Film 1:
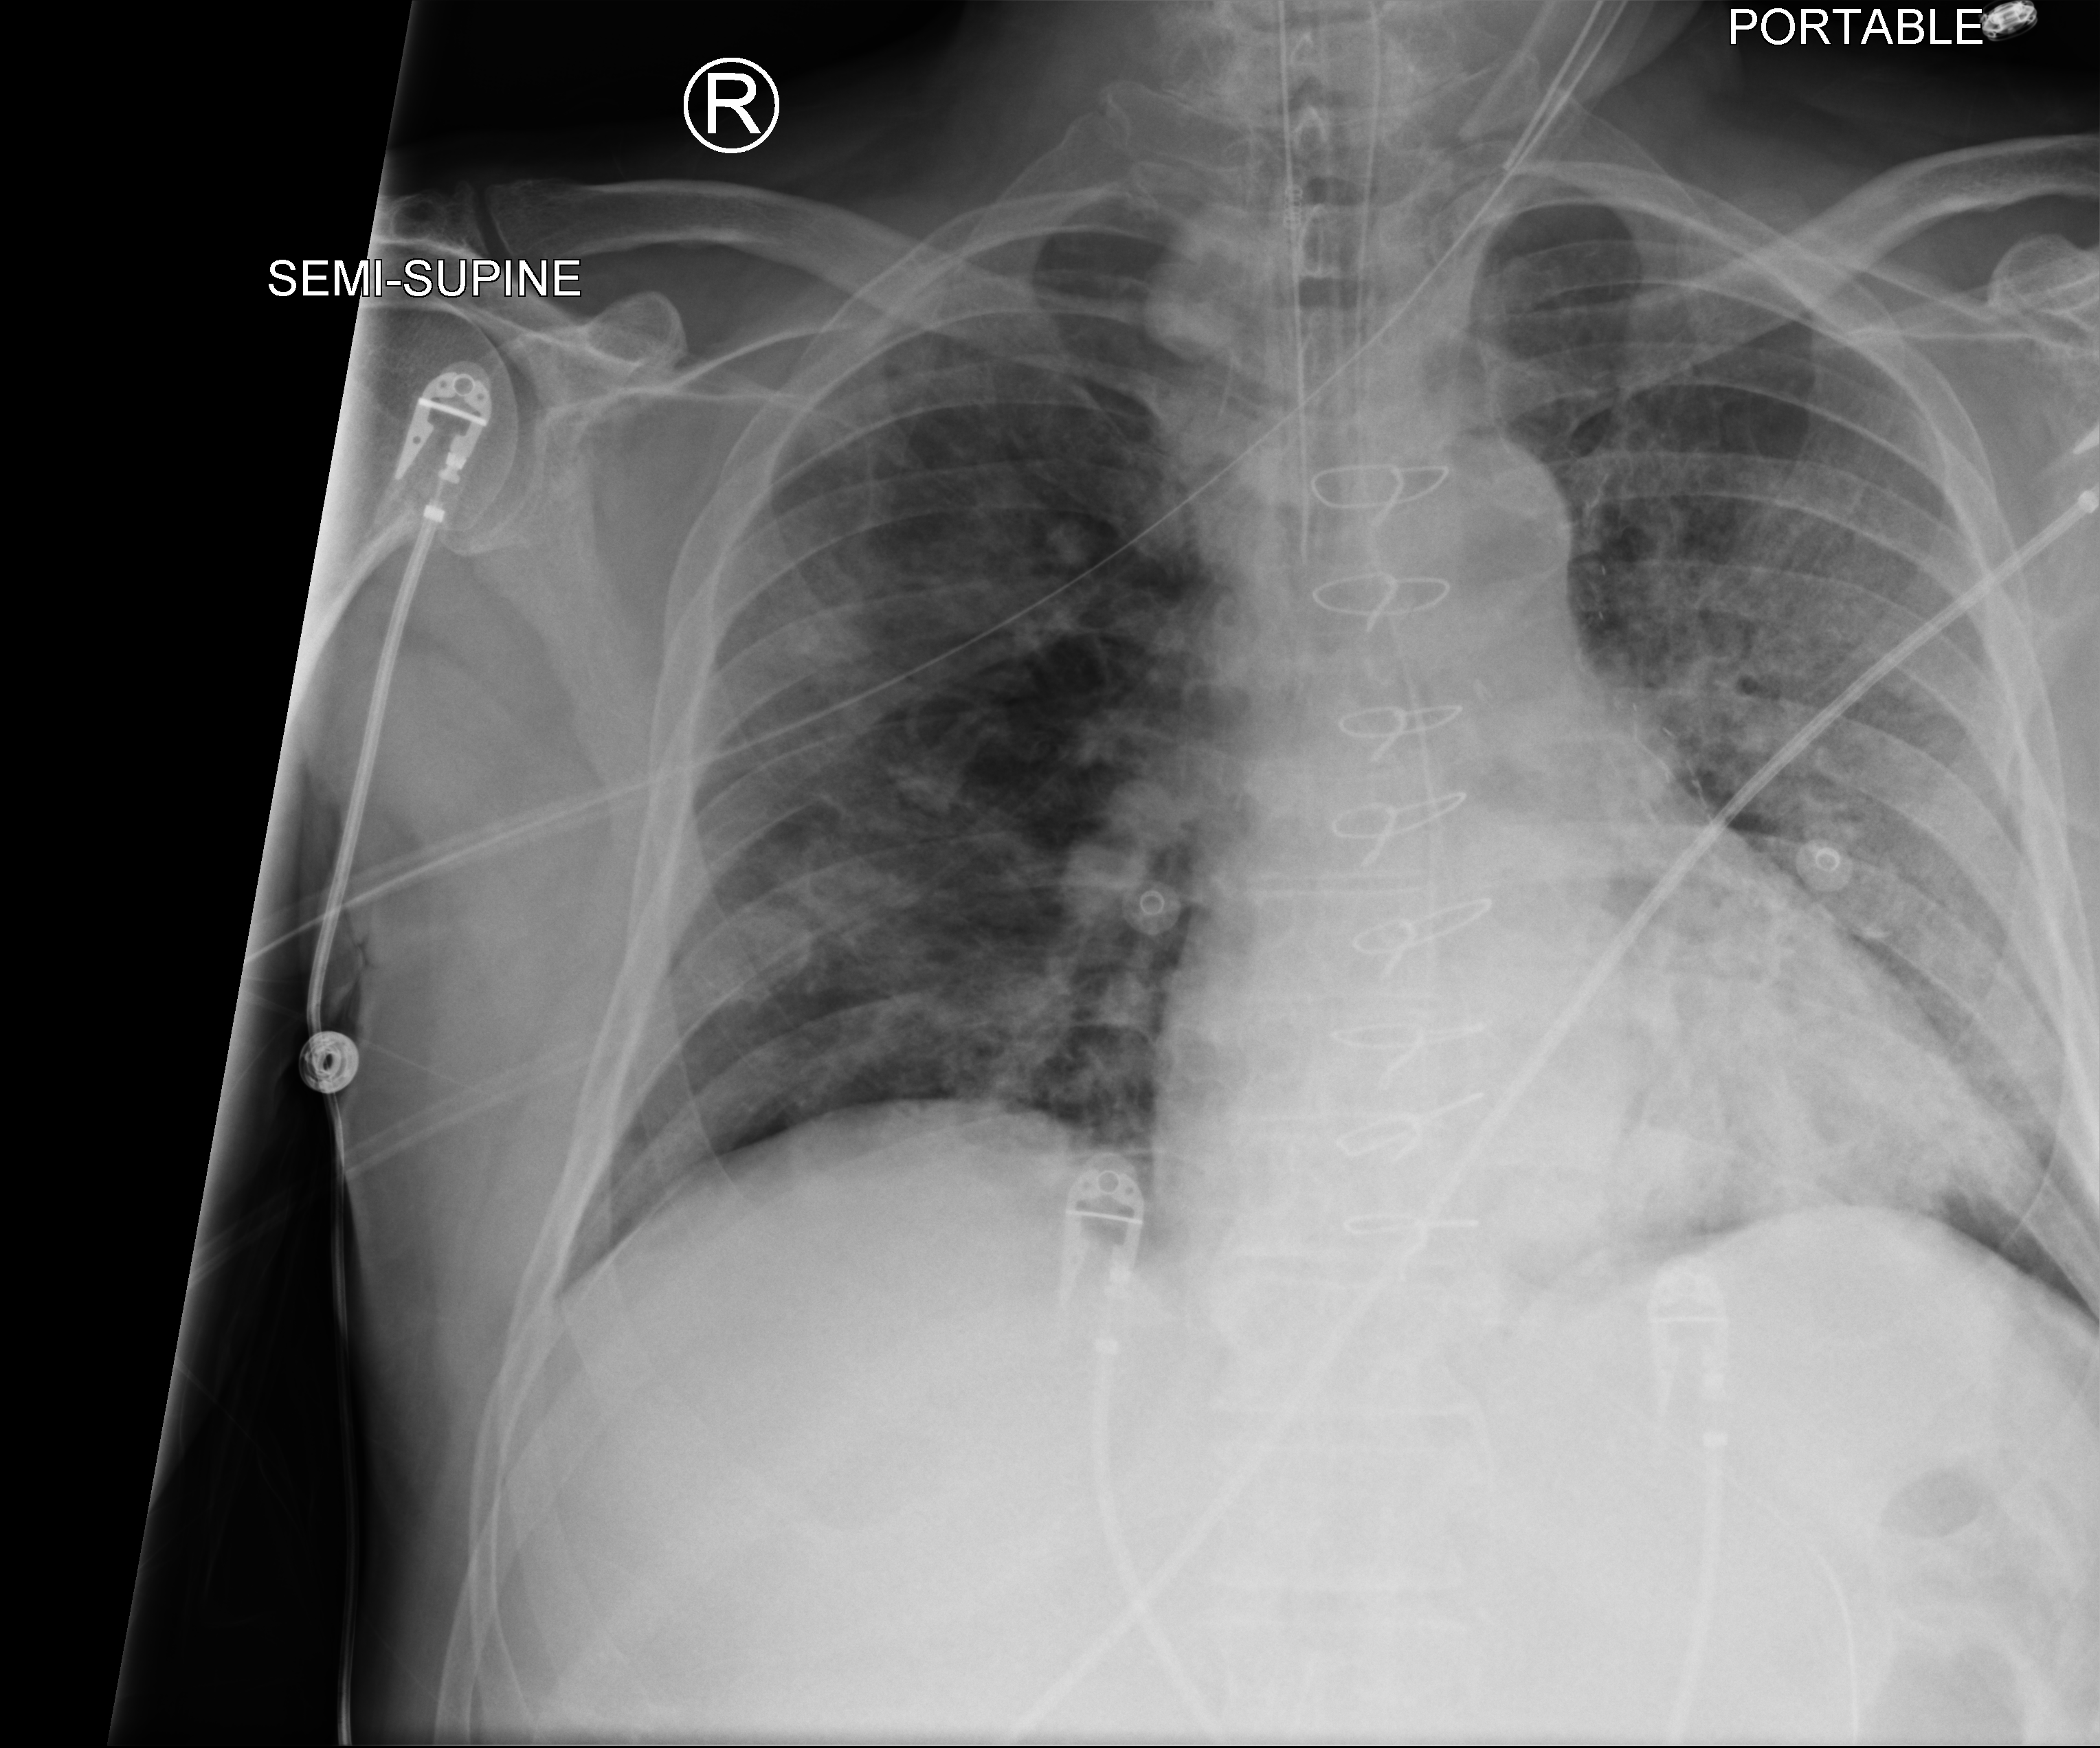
Frontal chest film.
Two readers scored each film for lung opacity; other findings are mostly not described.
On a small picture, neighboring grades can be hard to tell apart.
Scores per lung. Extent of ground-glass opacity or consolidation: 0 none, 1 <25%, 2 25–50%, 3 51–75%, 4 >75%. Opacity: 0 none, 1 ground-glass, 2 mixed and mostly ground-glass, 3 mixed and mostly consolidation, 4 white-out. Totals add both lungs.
Reader 1: extent right 2, left 3 (total 5); opacity right 1, left 1 (total 2).
Reader 2: extent right 4, left 3 (total 7); opacity right 1, left 2 (total 3).
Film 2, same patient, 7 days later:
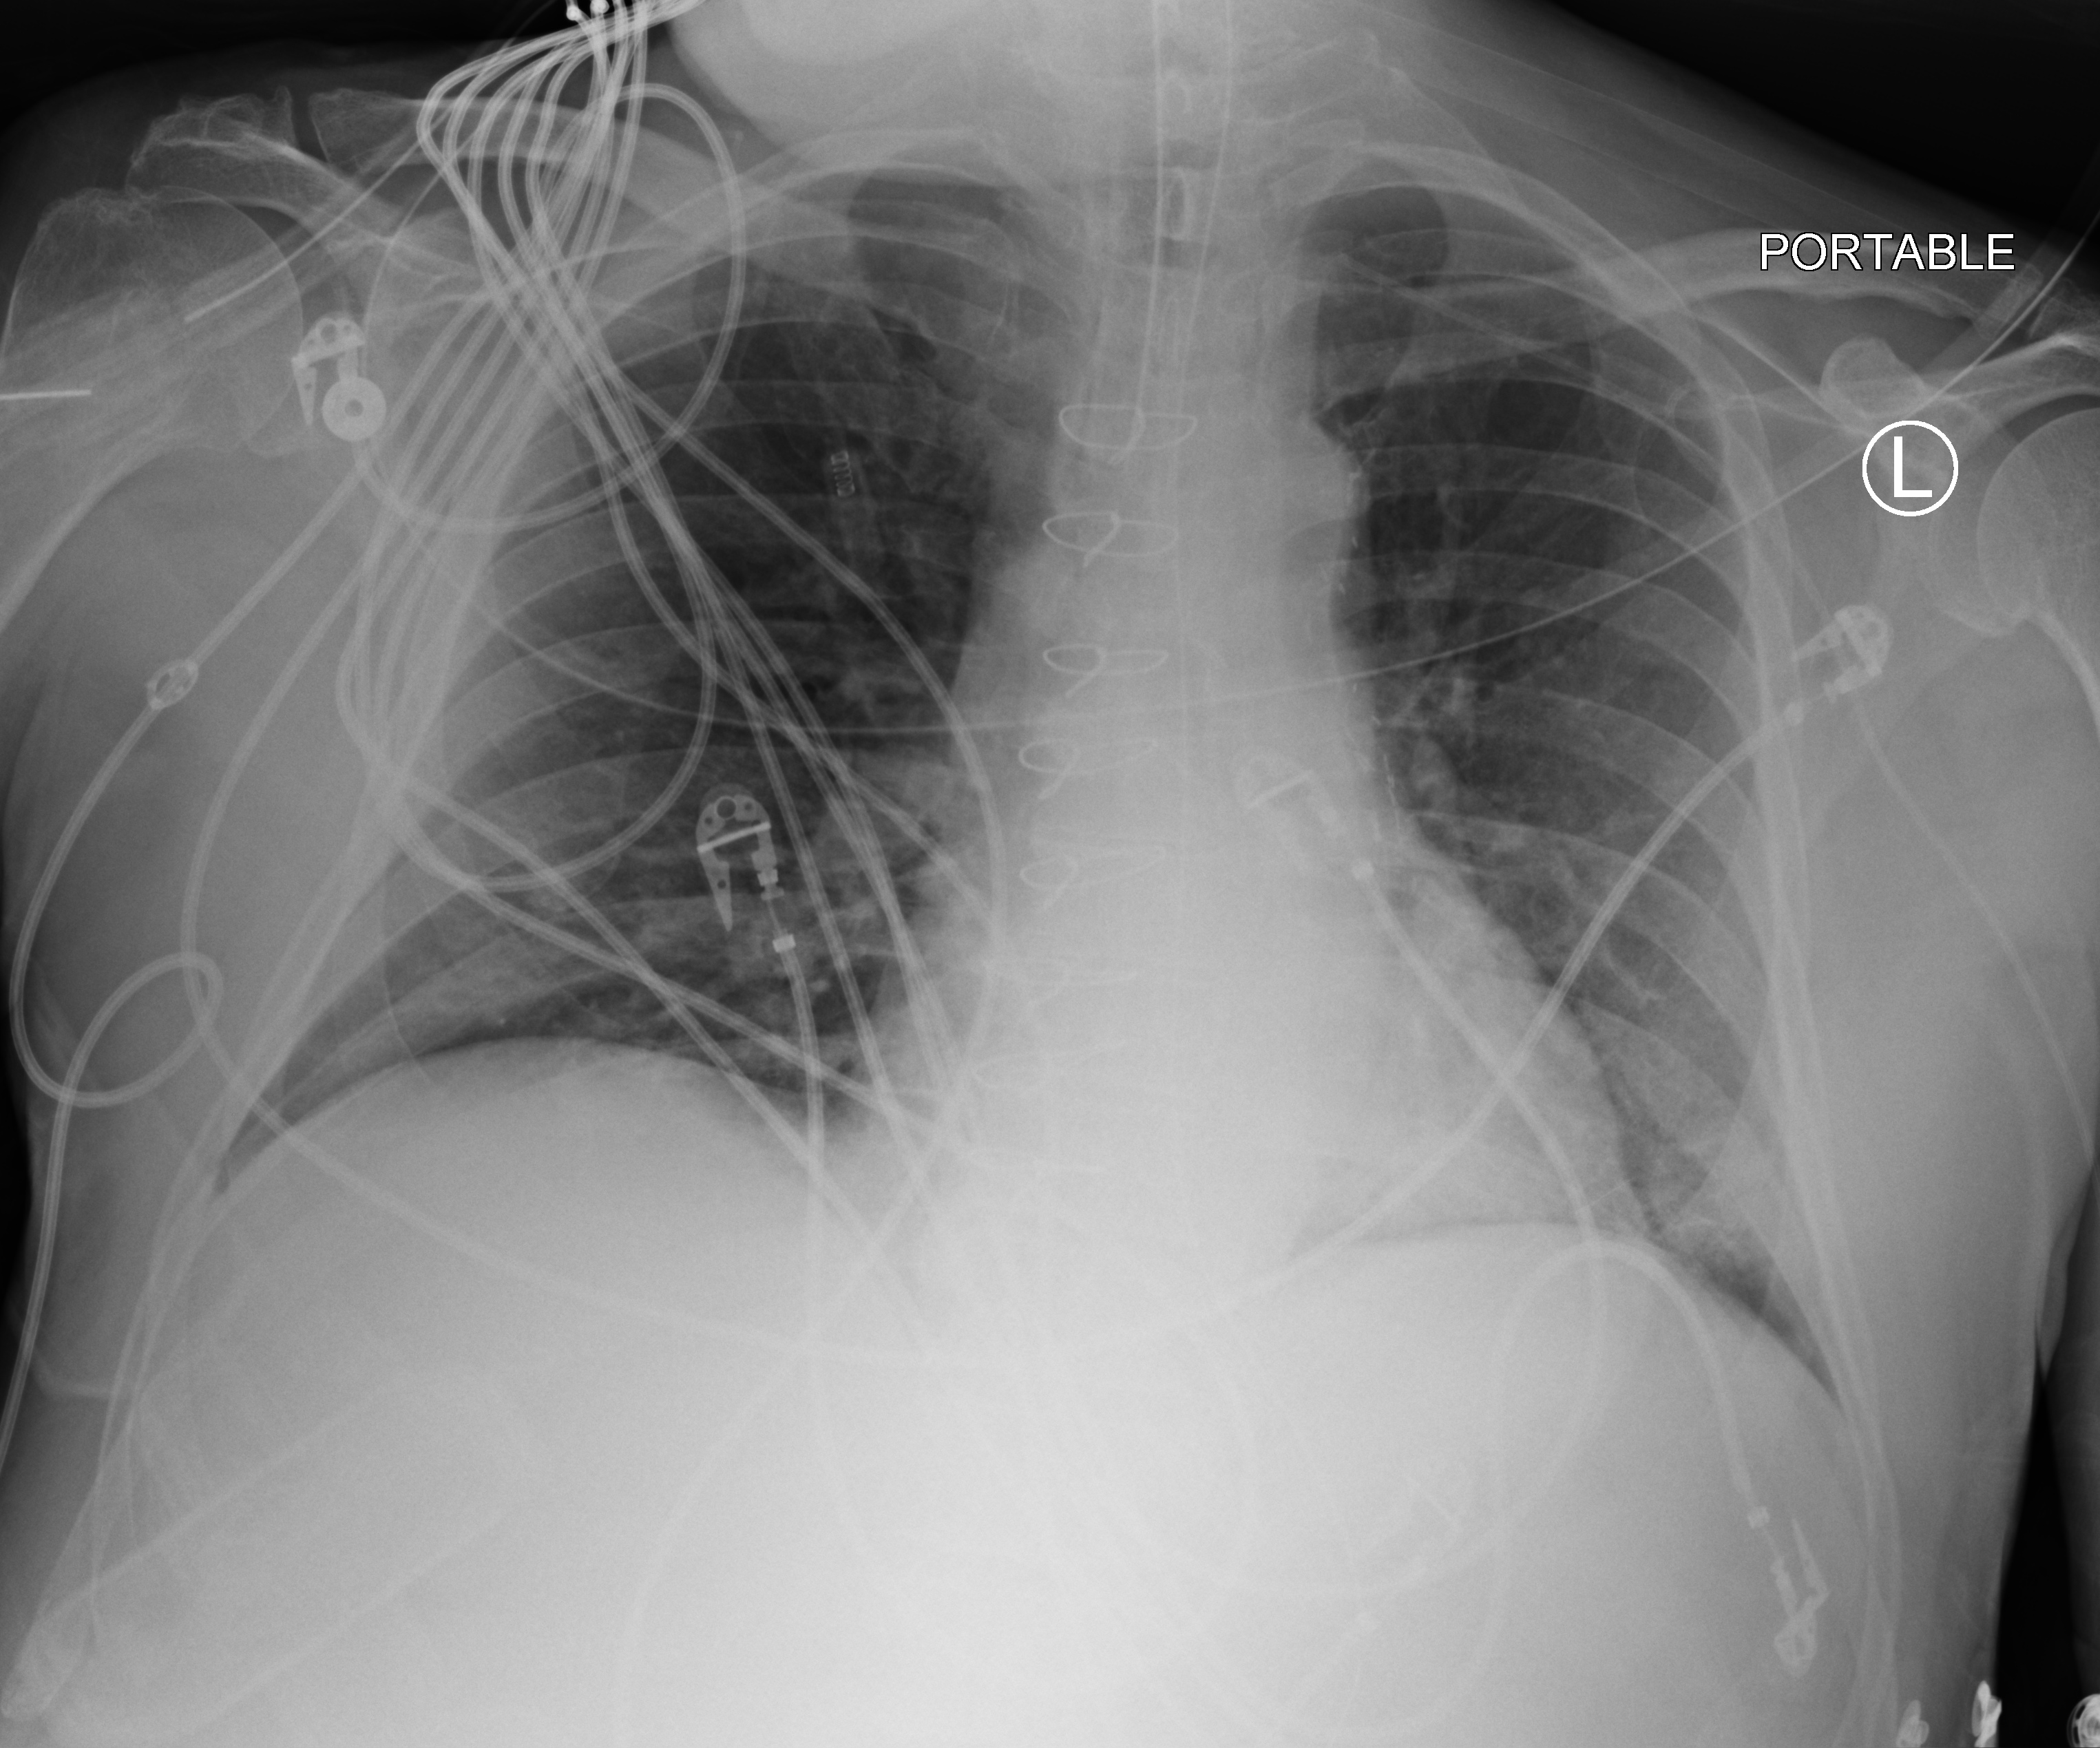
Reader 1: extent right 1, left 1 (total 2); opacity right 1, left 1 (total 2).
Reader 2: extent right 1, left 1 (total 2); opacity right 1, left 1 (total 2).
Mean total extent fell from 6 of 8 on the first film to 2 on the last.